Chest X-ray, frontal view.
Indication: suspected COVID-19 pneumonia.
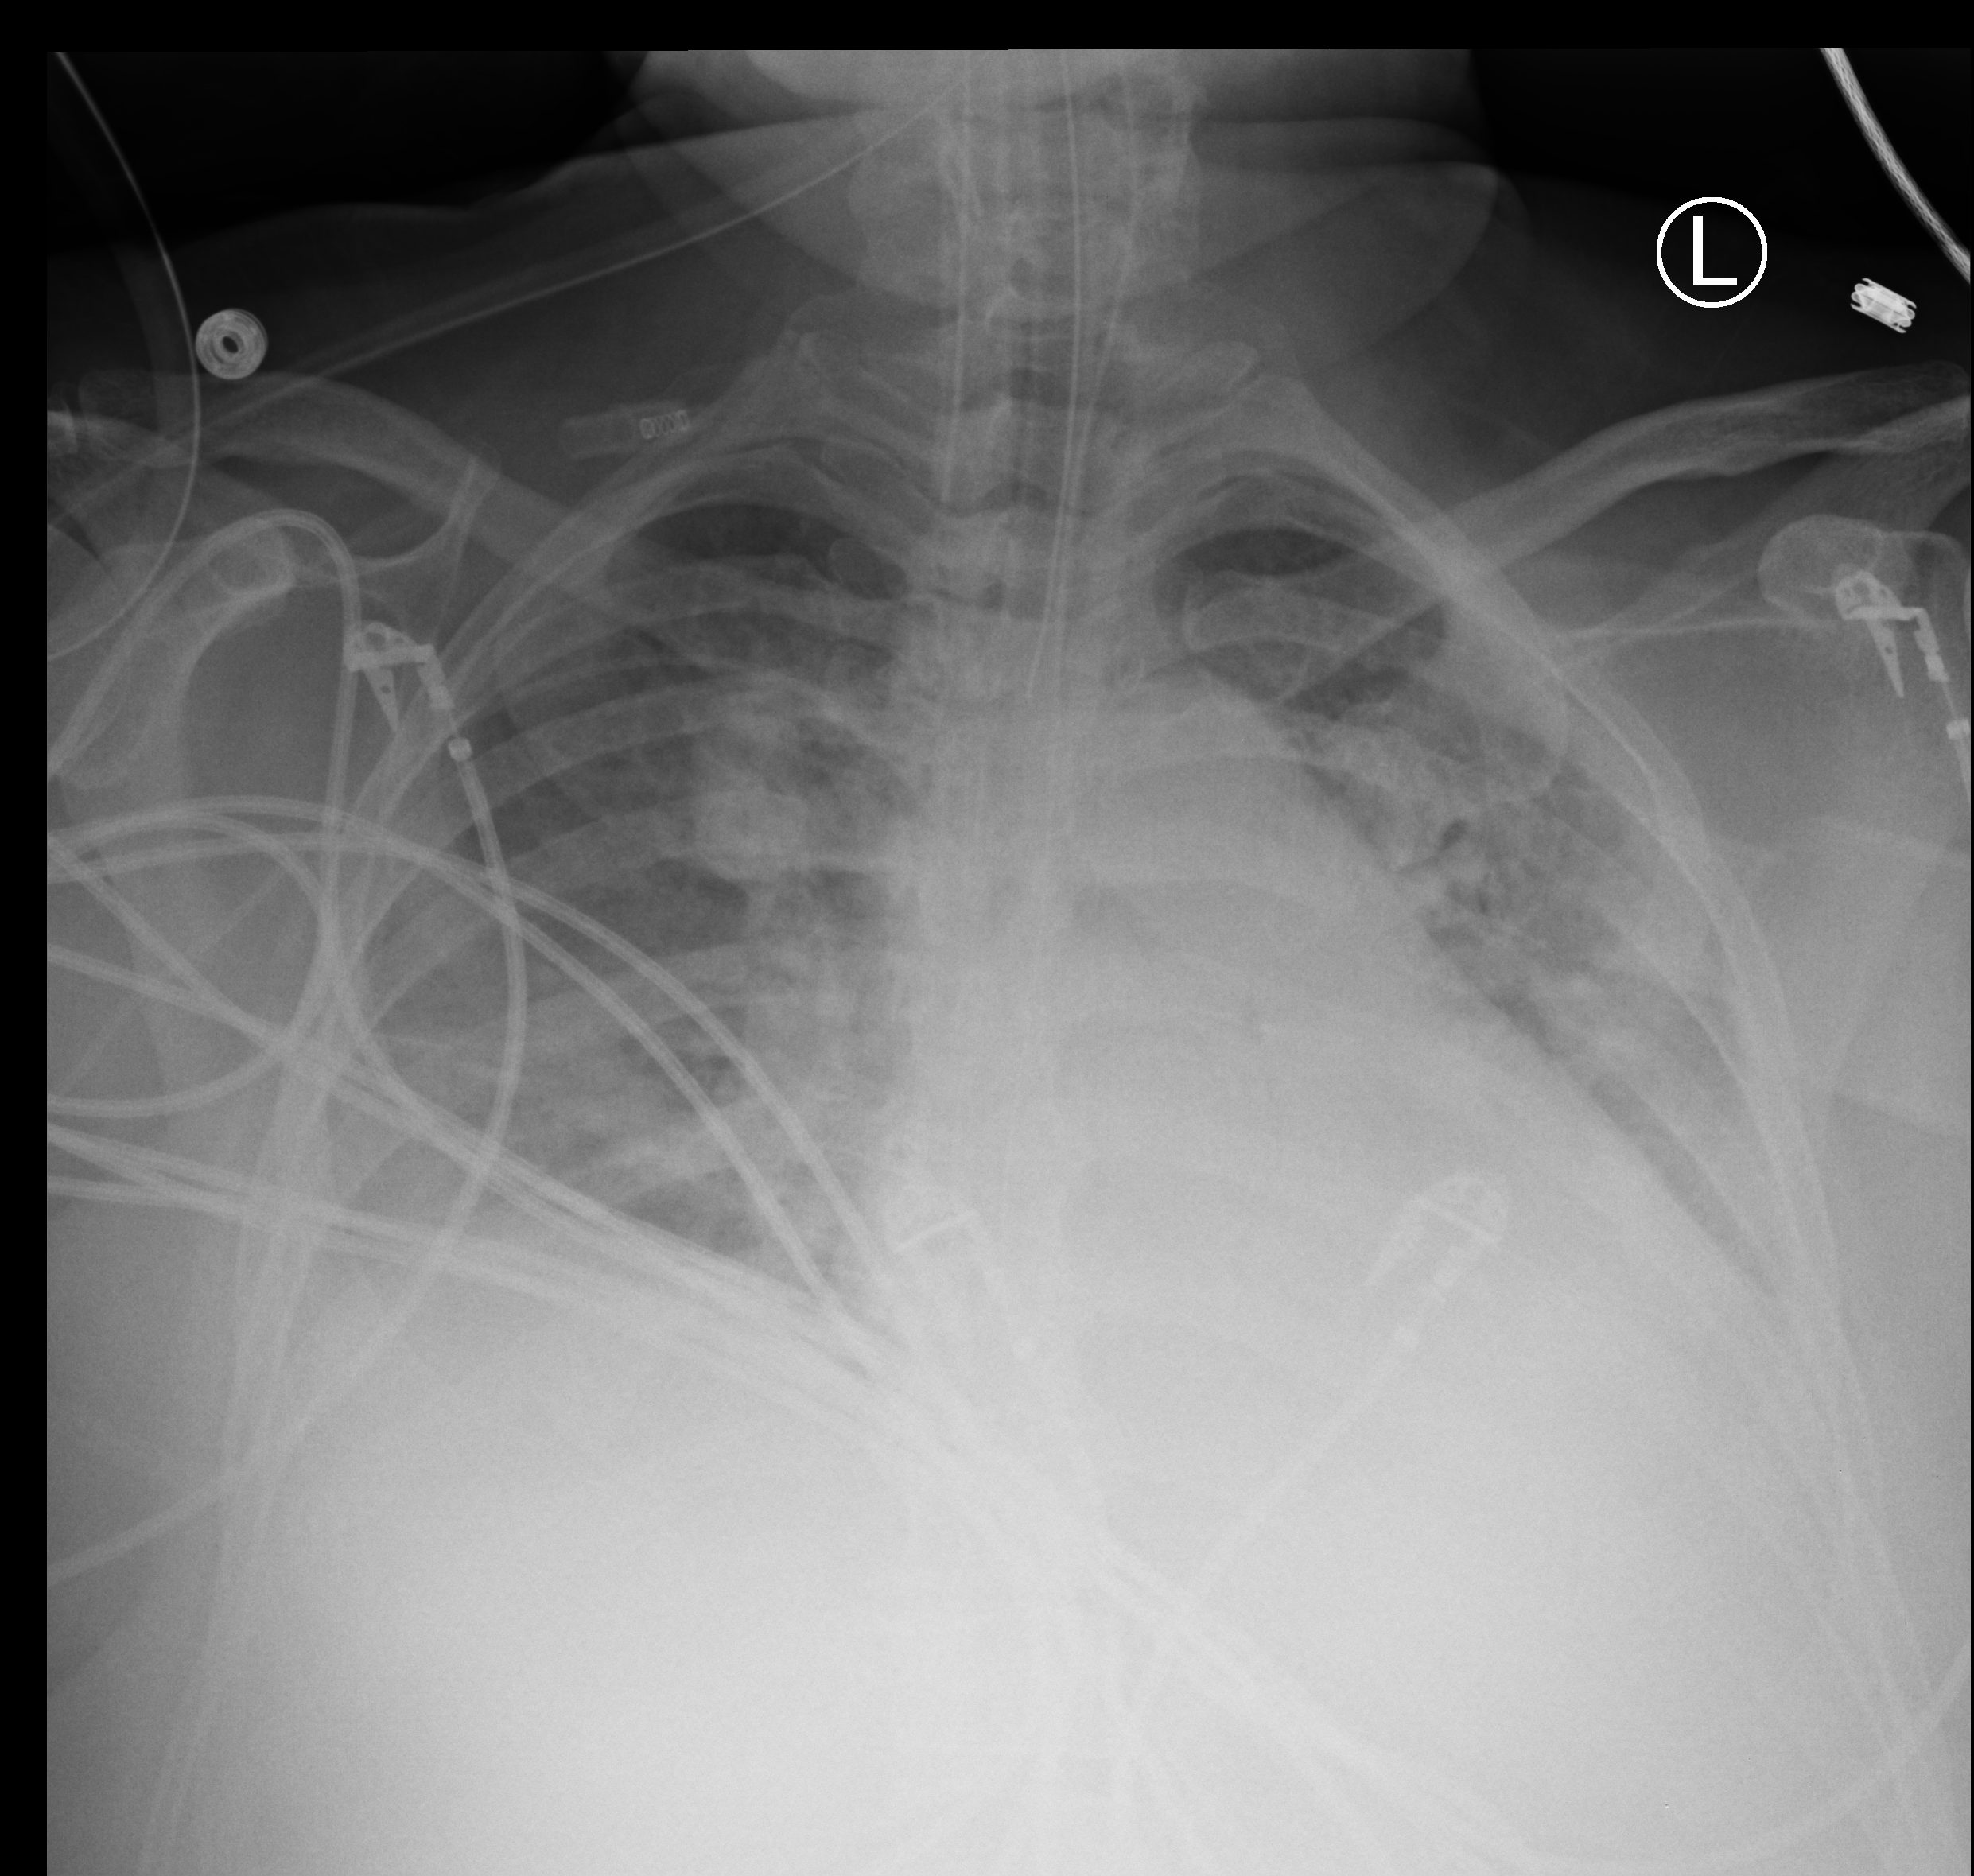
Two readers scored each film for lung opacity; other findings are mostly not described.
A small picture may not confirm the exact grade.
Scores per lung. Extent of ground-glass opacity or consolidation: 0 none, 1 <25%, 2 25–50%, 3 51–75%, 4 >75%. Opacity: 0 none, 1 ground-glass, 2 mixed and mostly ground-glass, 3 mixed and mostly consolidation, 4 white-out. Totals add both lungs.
Reader 1: extent right 3, left 3 (total 6); opacity right 2, left 3 (total 5).
Reader 2: extent right 3, left 4 (total 7); opacity right 3, left 3 (total 6).